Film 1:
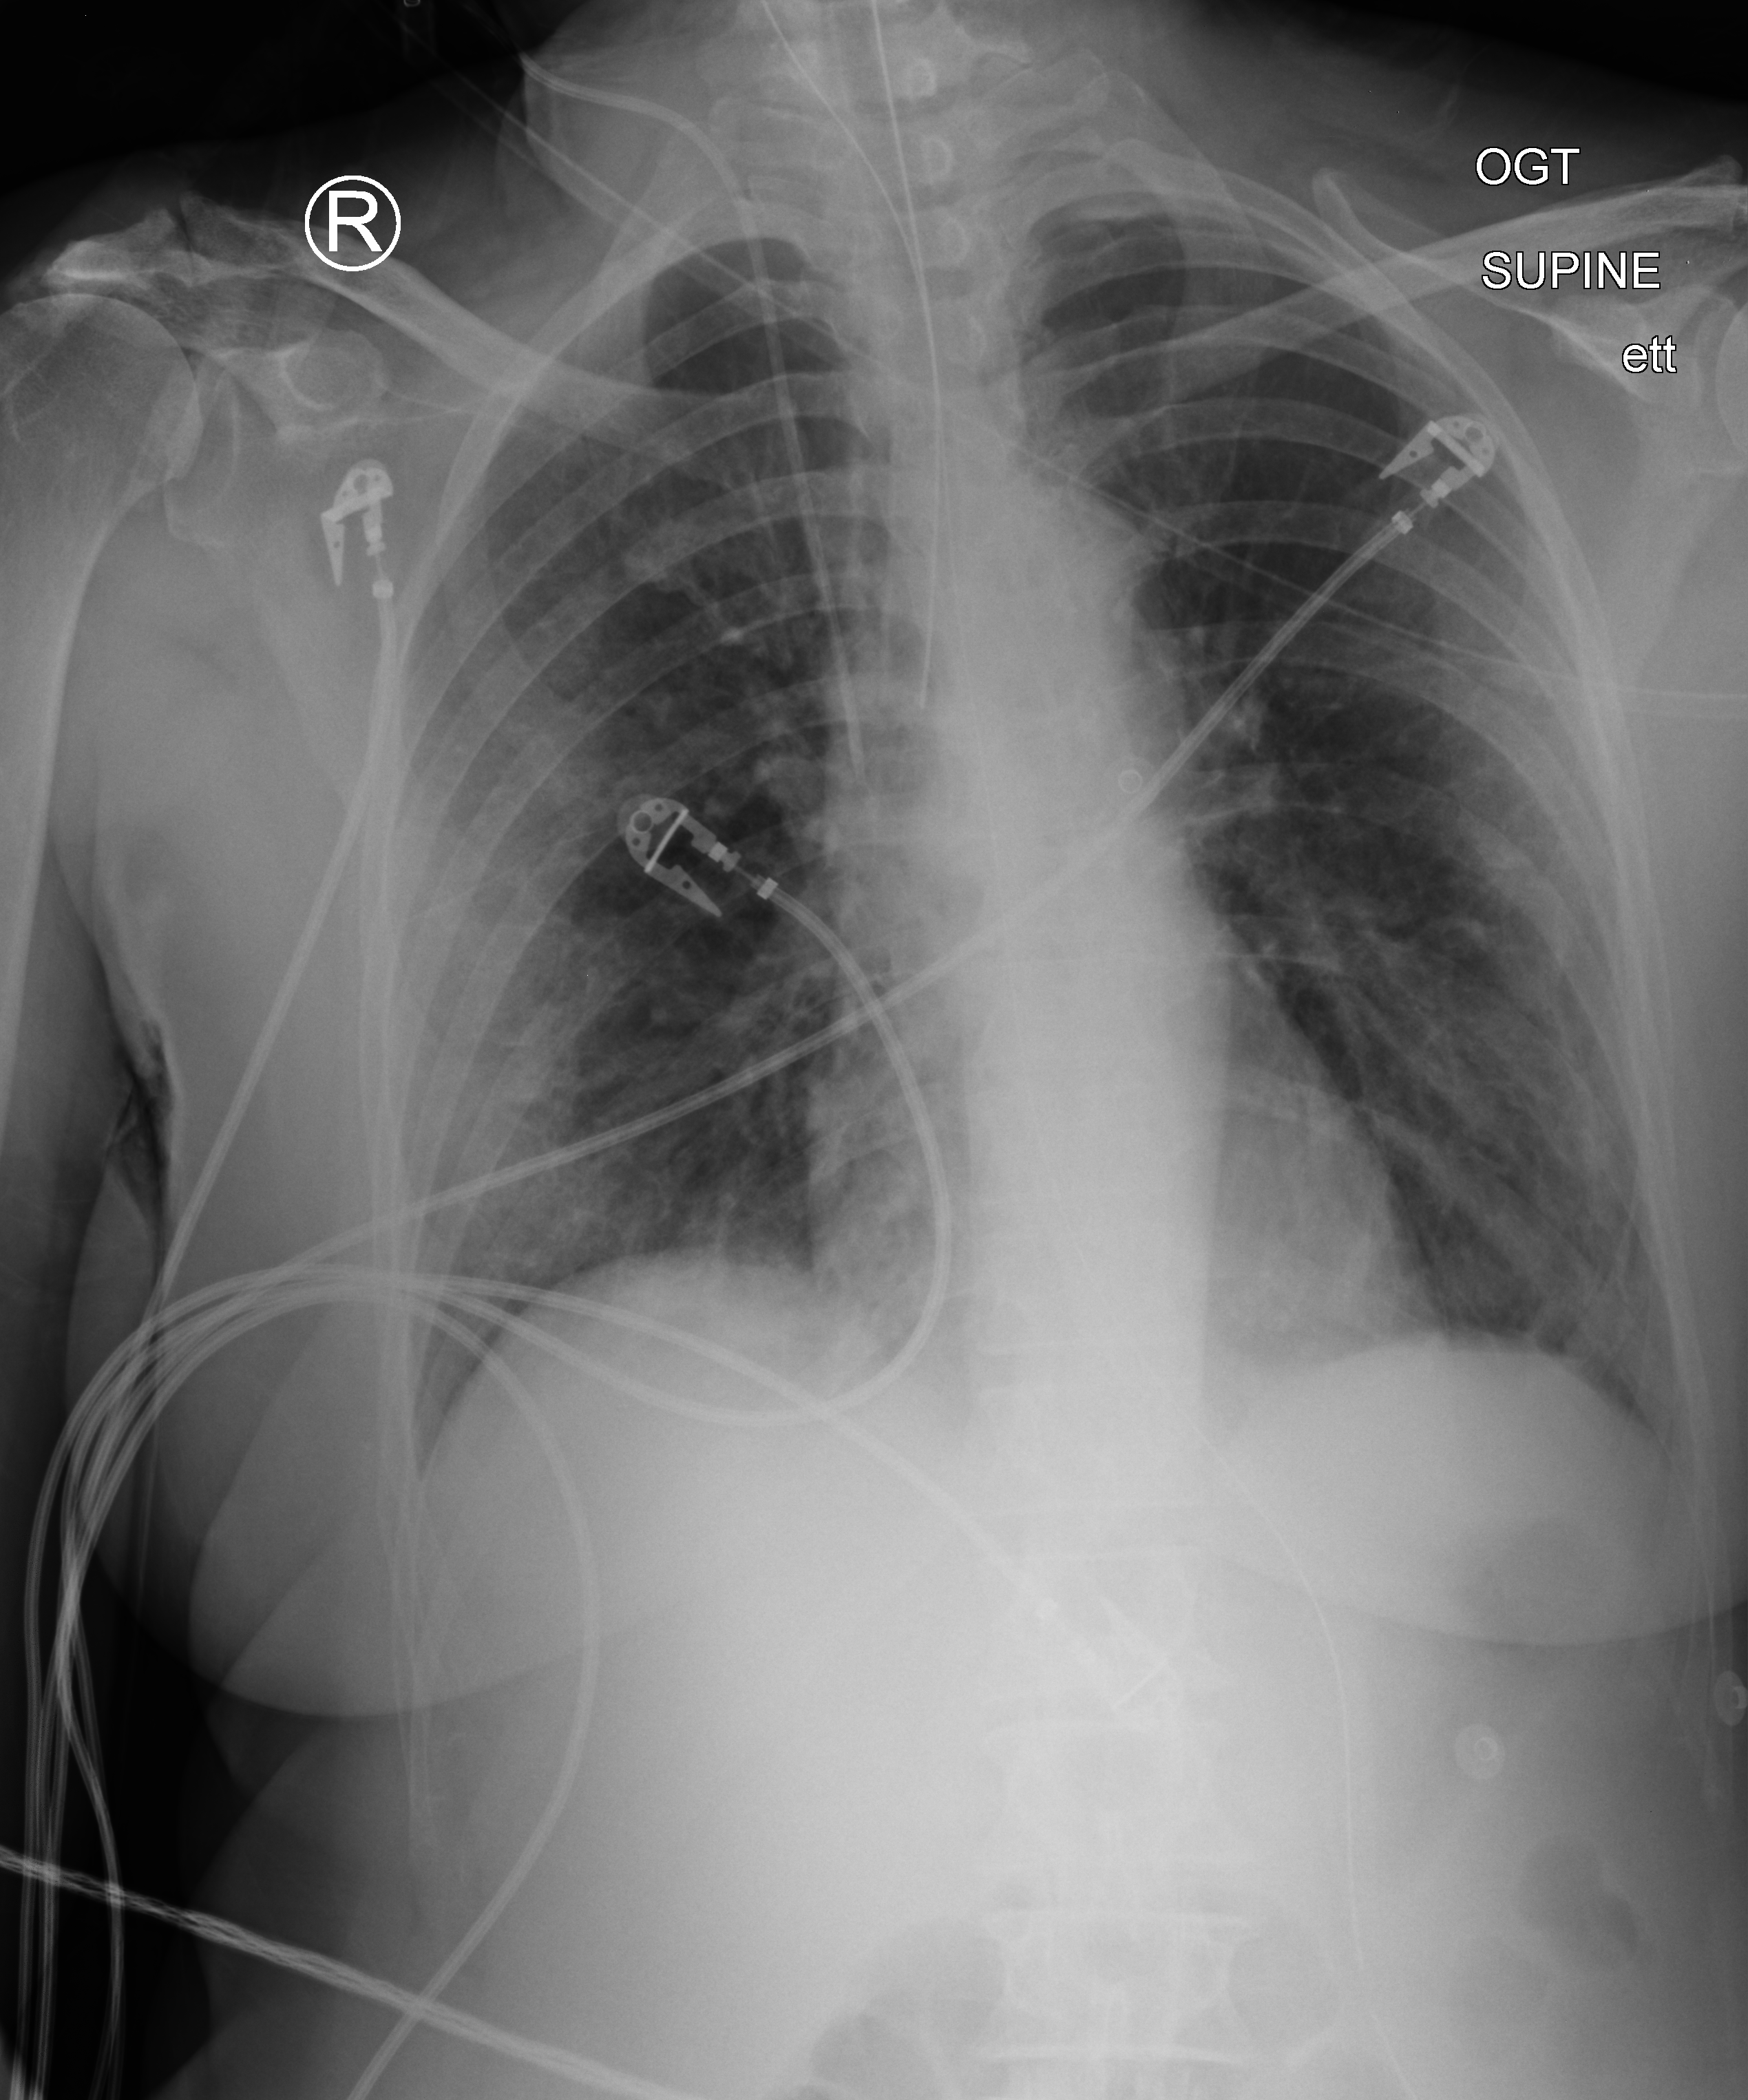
Chest X-ray, frontal view.
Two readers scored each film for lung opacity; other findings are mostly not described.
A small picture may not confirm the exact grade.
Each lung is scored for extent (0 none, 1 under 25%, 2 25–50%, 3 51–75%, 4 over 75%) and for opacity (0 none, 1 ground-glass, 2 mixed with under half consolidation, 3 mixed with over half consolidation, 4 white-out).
Reader 1: extent right 3, left 2 (total 5); opacity right 1, left 1 (total 2).
Reader 2: extent right 2, left 1 (total 3); opacity right 1, left 1 (total 2).
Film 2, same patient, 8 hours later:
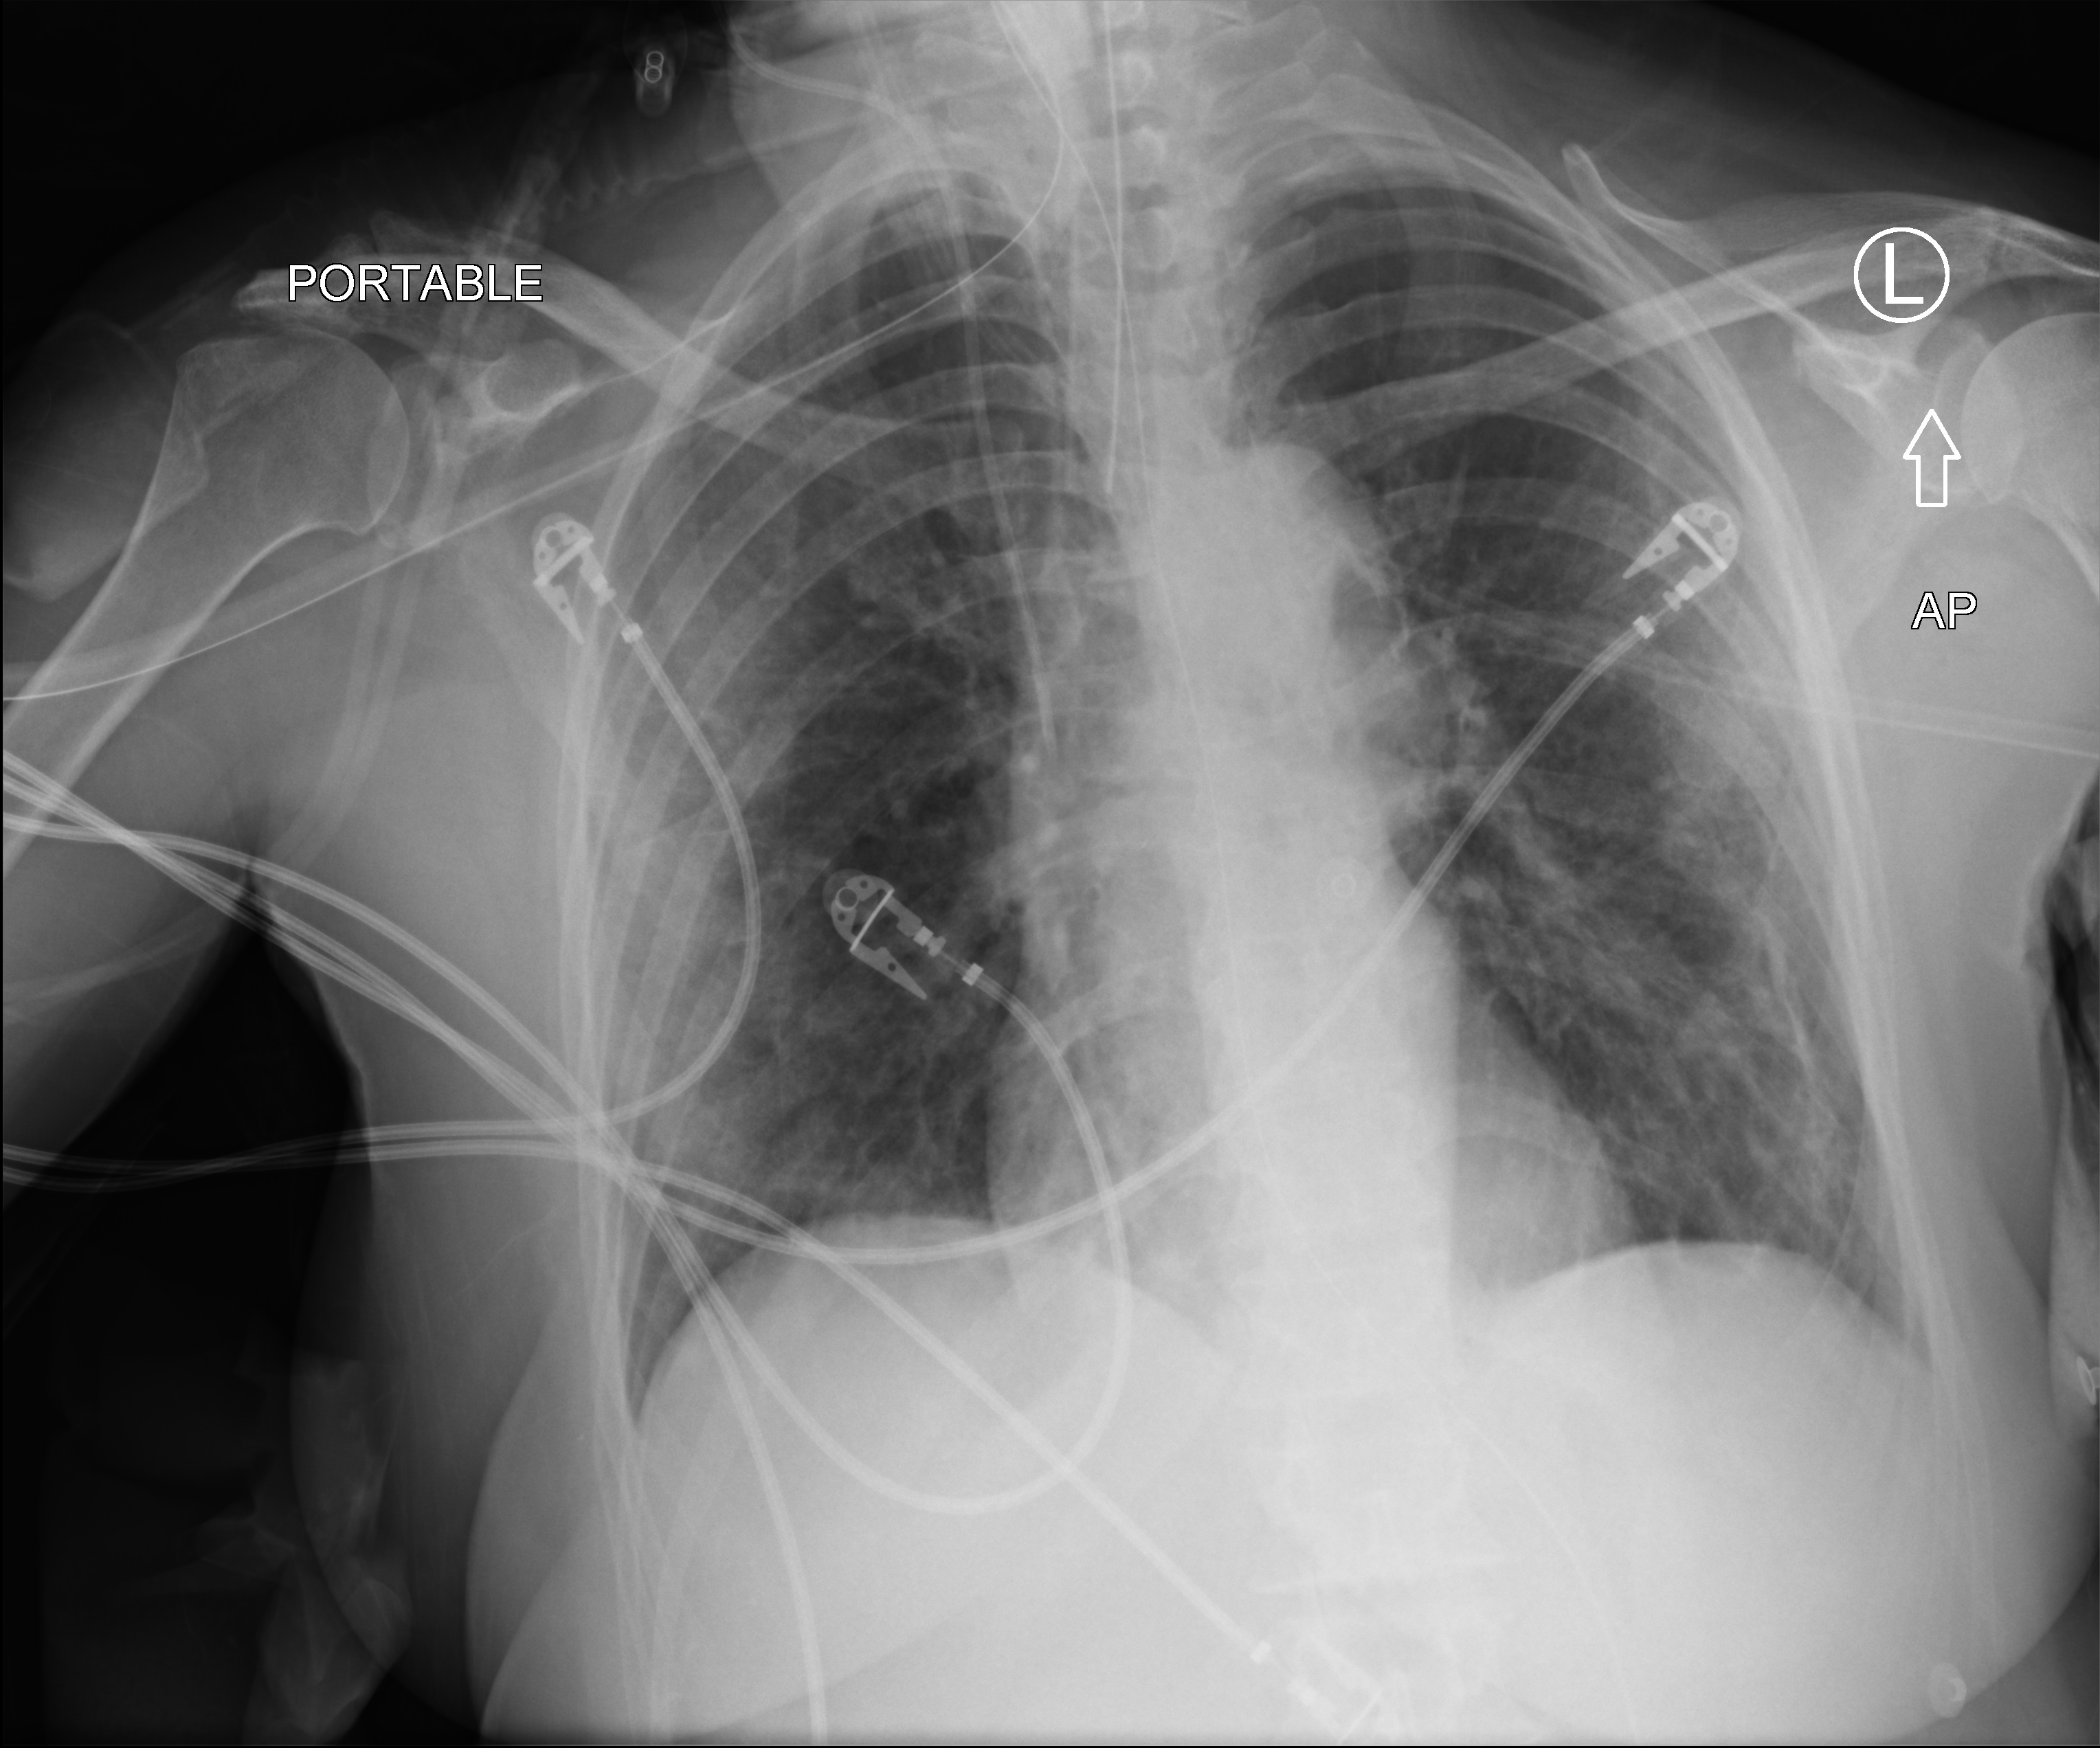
Reader 1: extent right 2, left 2 (total 4); opacity right 1, left 1 (total 2).
Reader 2: extent right 2, left 2 (total 4); opacity right 1, left 1 (total 2).
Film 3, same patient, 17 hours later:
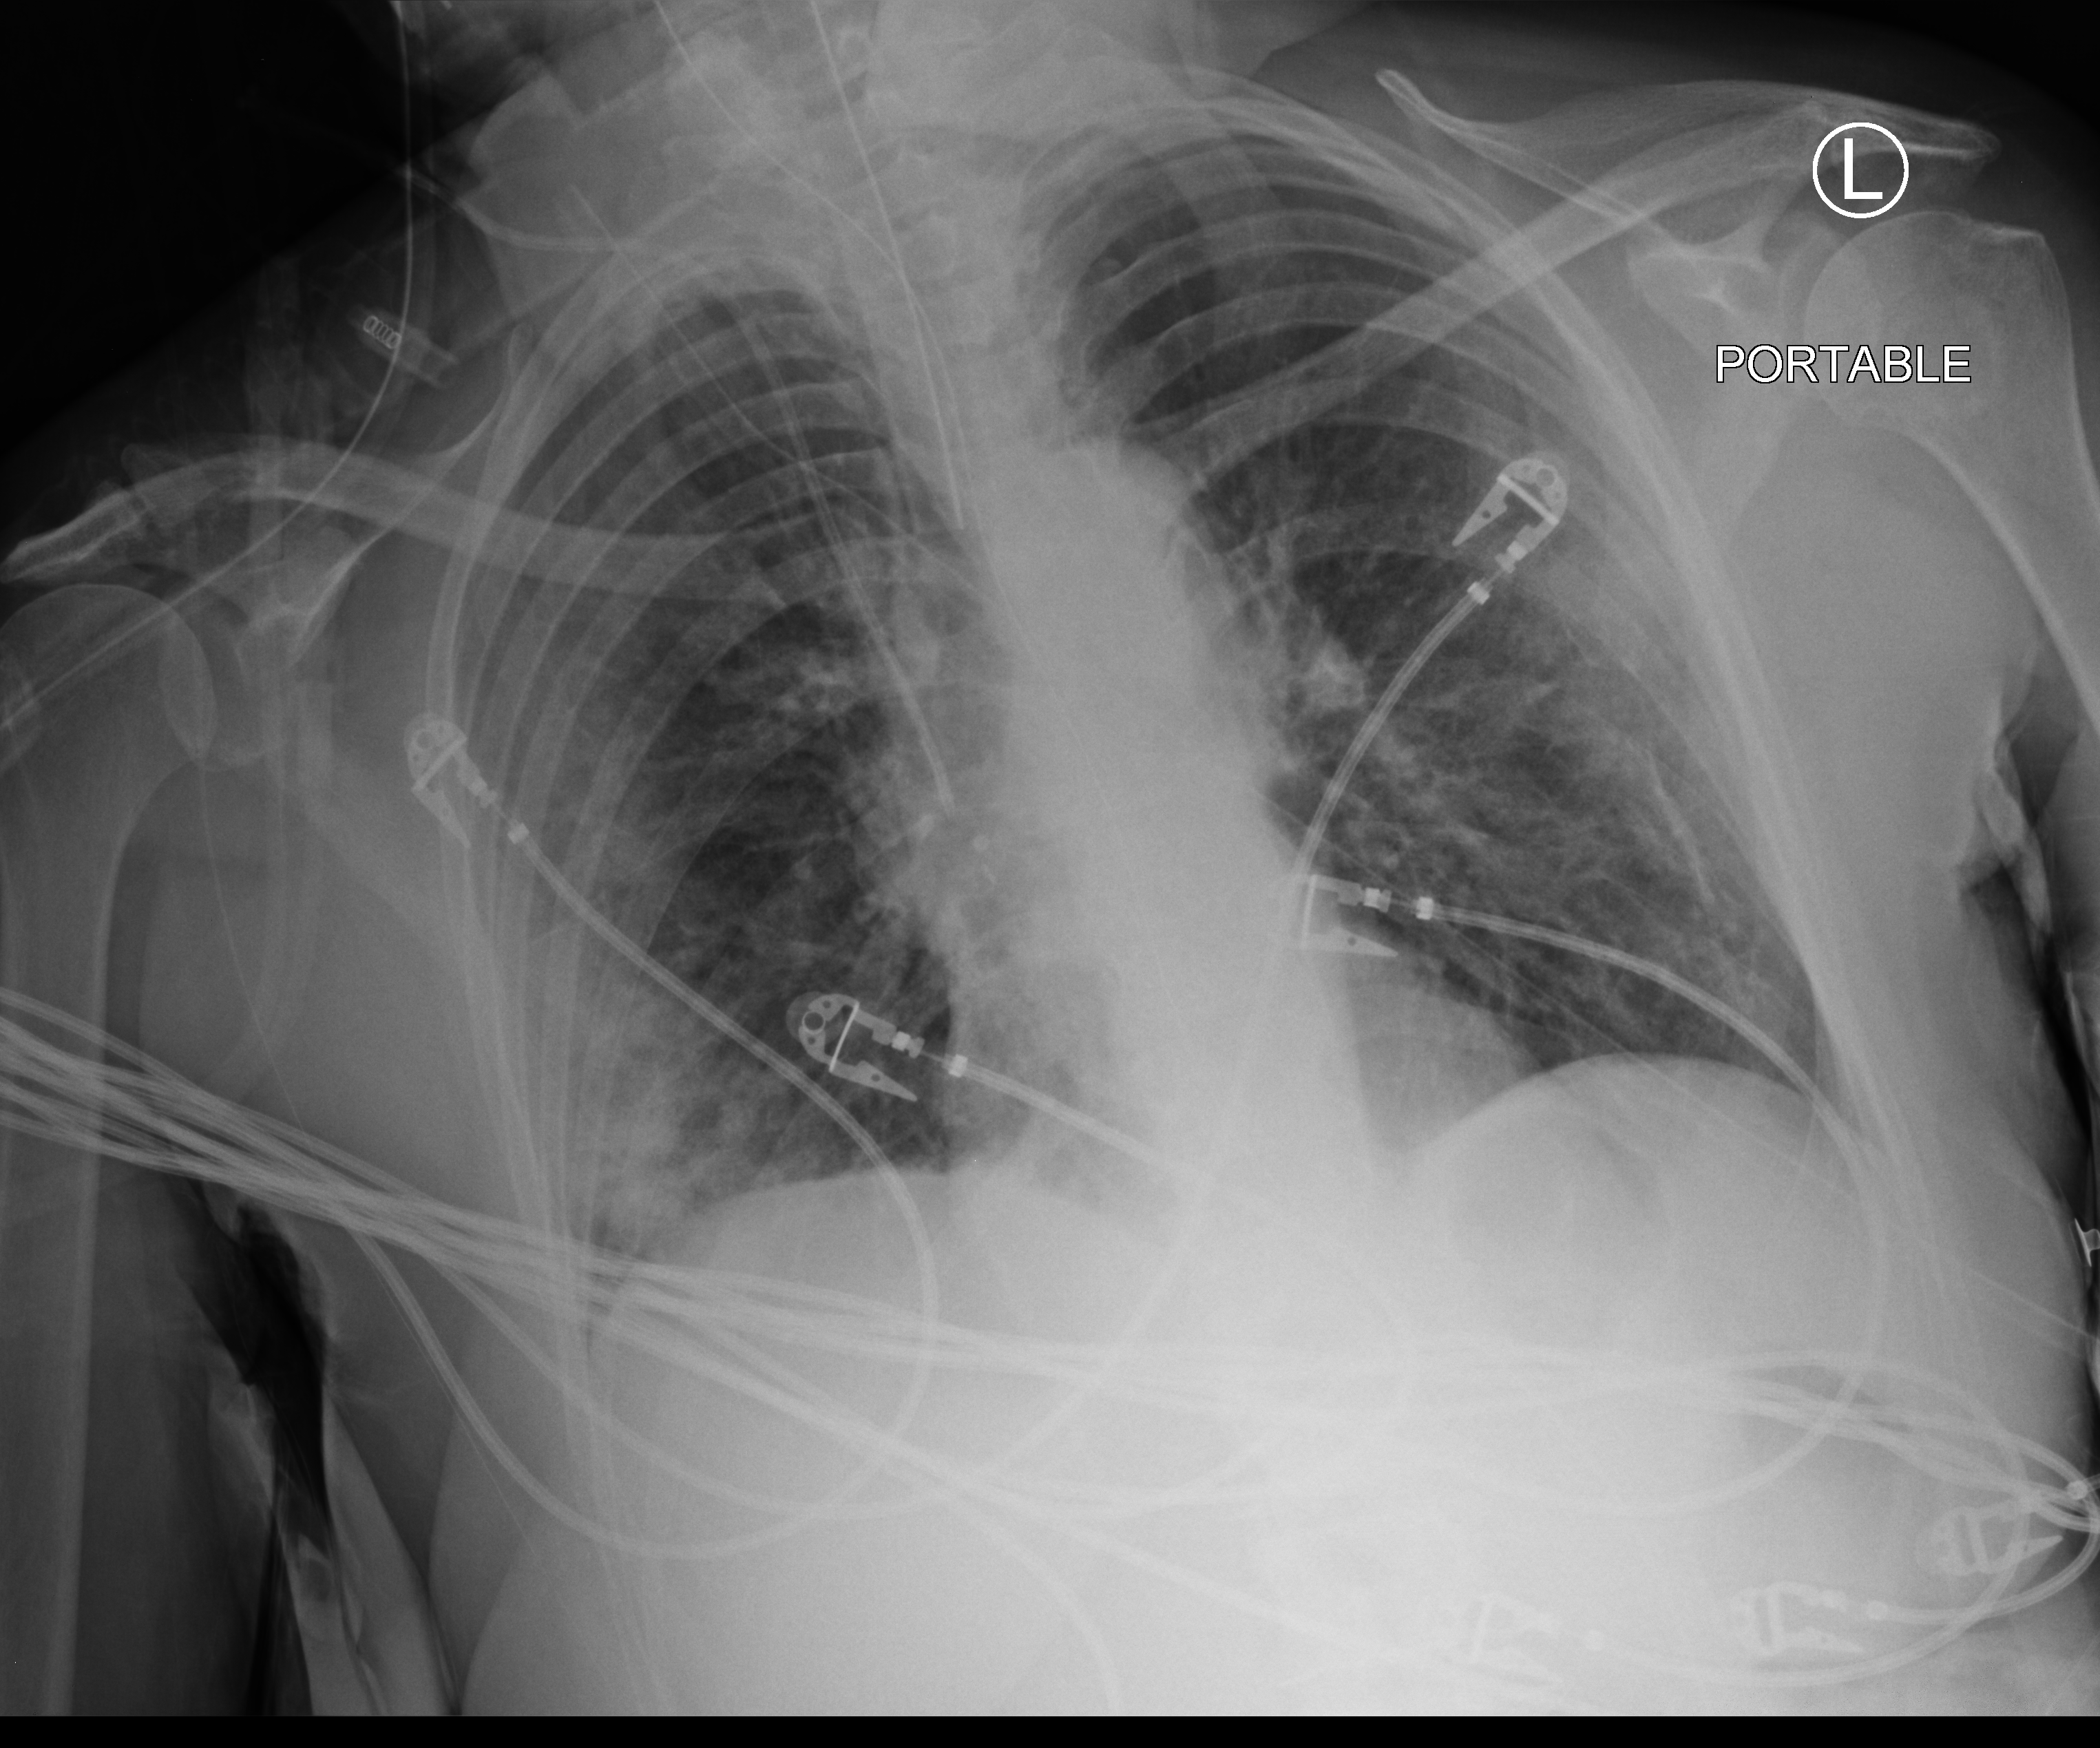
Reader 1: extent right 2, left 2 (total 4); opacity right 2, left 1 (total 3).
Reader 2: extent right 1, left 1 (total 2); opacity right 2, left 1 (total 3).
Mean total extent fell from 4 of 8 on the first film to 3 on the last.